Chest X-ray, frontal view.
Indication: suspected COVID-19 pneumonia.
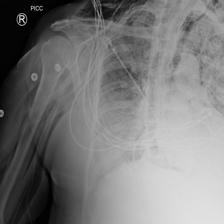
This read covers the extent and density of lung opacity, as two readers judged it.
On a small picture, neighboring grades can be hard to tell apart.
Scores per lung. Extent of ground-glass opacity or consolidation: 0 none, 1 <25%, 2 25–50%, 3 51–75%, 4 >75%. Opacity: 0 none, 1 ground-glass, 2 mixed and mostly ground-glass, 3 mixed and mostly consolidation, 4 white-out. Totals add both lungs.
Reader 1: extent right 3, left 4 (total 7); opacity right 3, left 3 (total 6).
Reader 2: extent right 4, left 4 (total 8); opacity right 3, left 3 (total 6).